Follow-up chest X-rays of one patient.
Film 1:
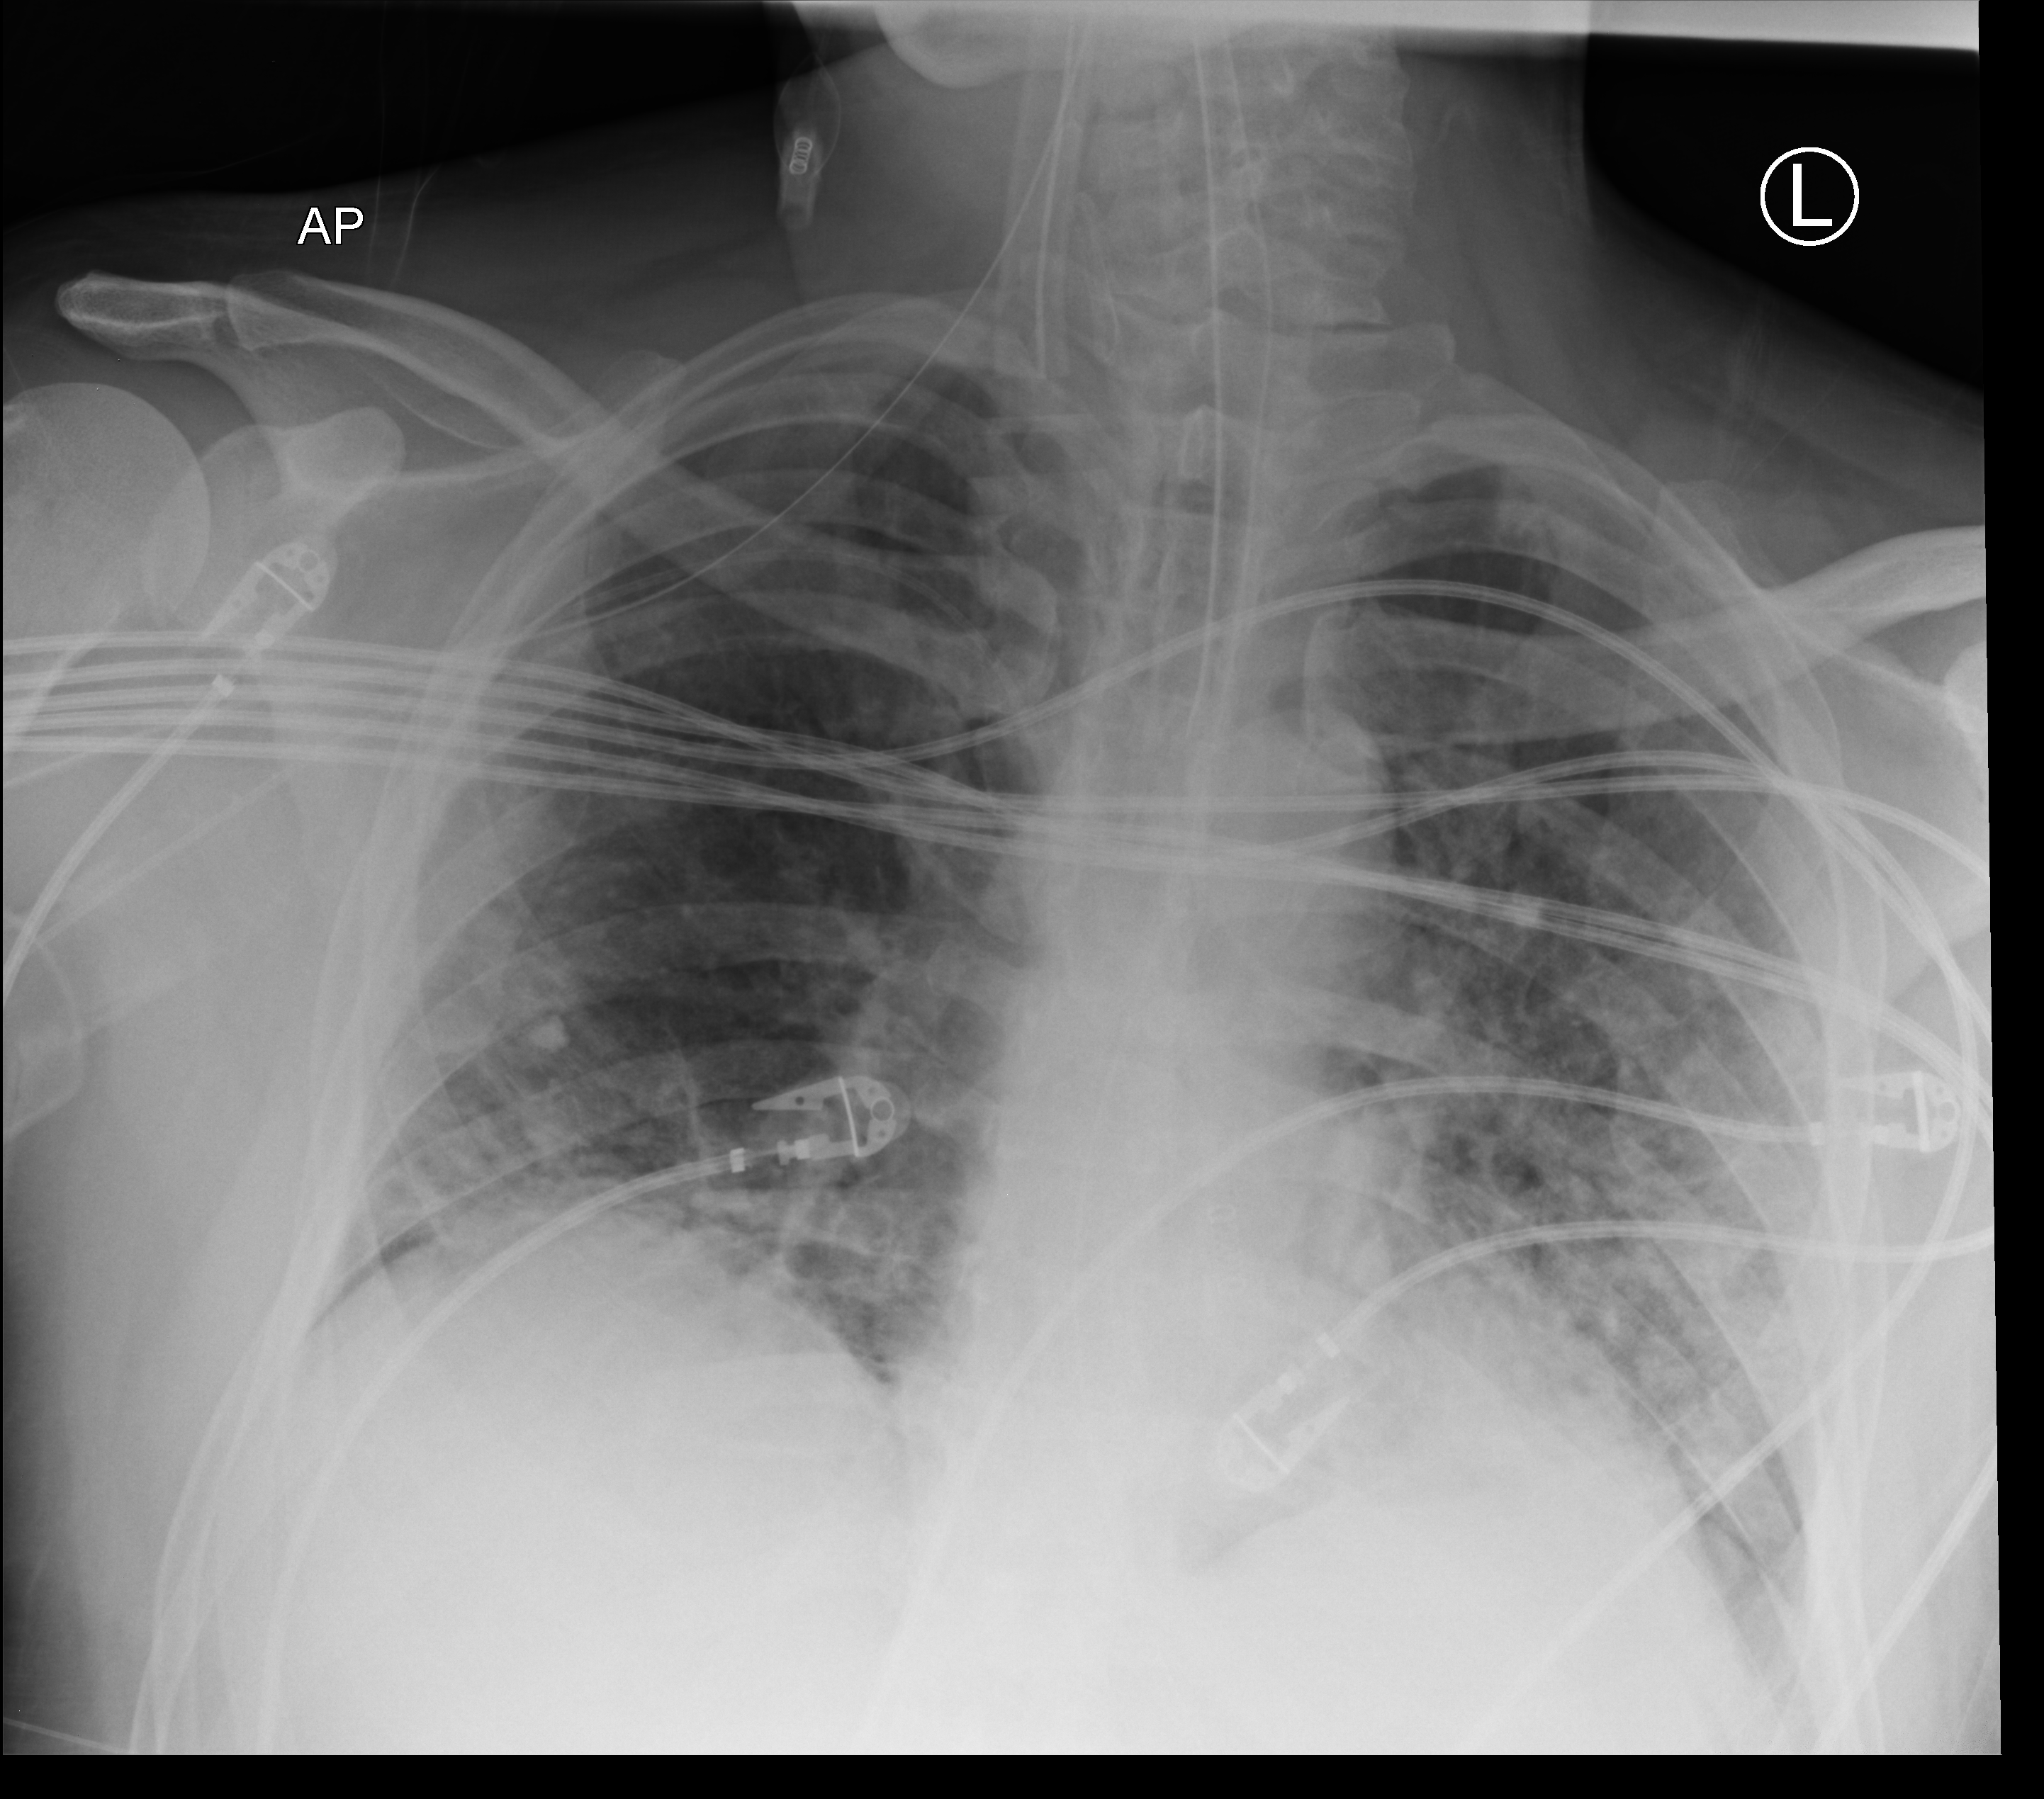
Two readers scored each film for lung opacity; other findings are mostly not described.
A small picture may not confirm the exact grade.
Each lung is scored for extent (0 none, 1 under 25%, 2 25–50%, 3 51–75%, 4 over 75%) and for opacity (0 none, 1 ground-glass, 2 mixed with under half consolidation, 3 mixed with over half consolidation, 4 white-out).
{"reads": [{"right_extent": 1, "right_opacity": 1, "left_extent": 2, "left_opacity": 2}, {"right_extent": 2, "right_opacity": 2, "left_extent": 3, "left_opacity": 3}]}
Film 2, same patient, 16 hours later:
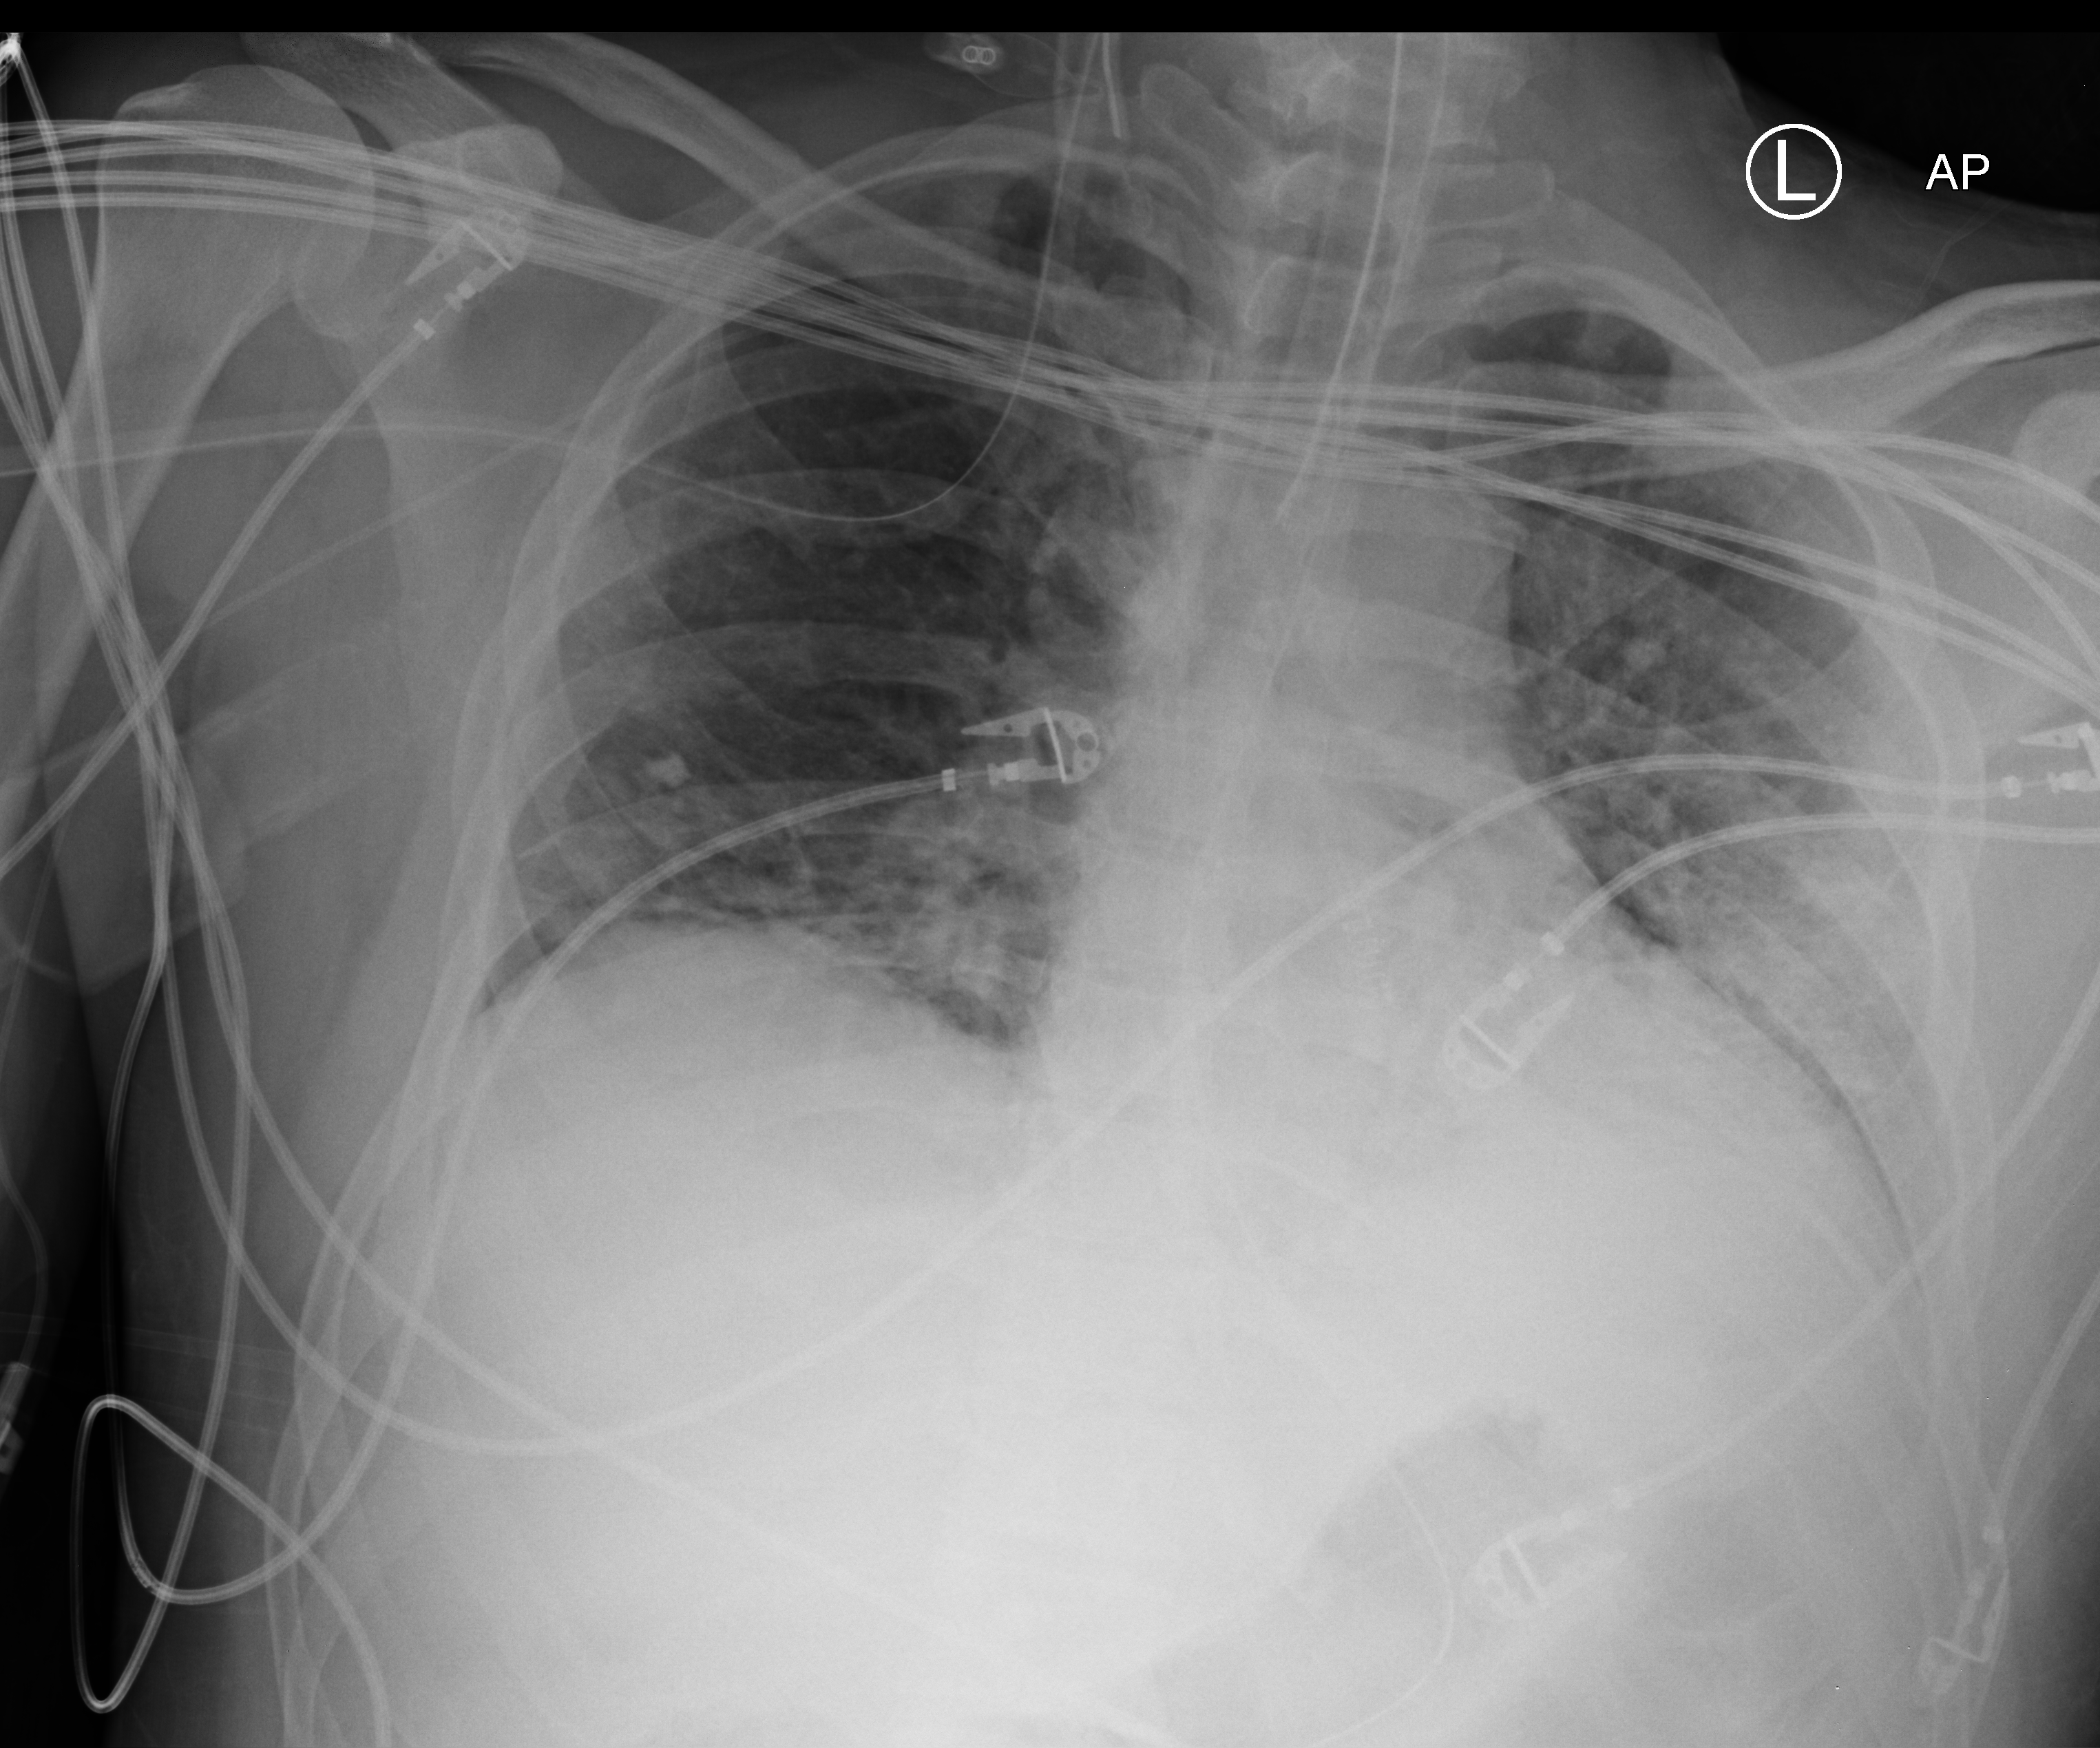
{"reads": [{"right_extent": 1, "right_opacity": 1, "left_extent": 3, "left_opacity": 2}, {"right_extent": 1, "right_opacity": 2, "left_extent": 3, "left_opacity": 3}]}
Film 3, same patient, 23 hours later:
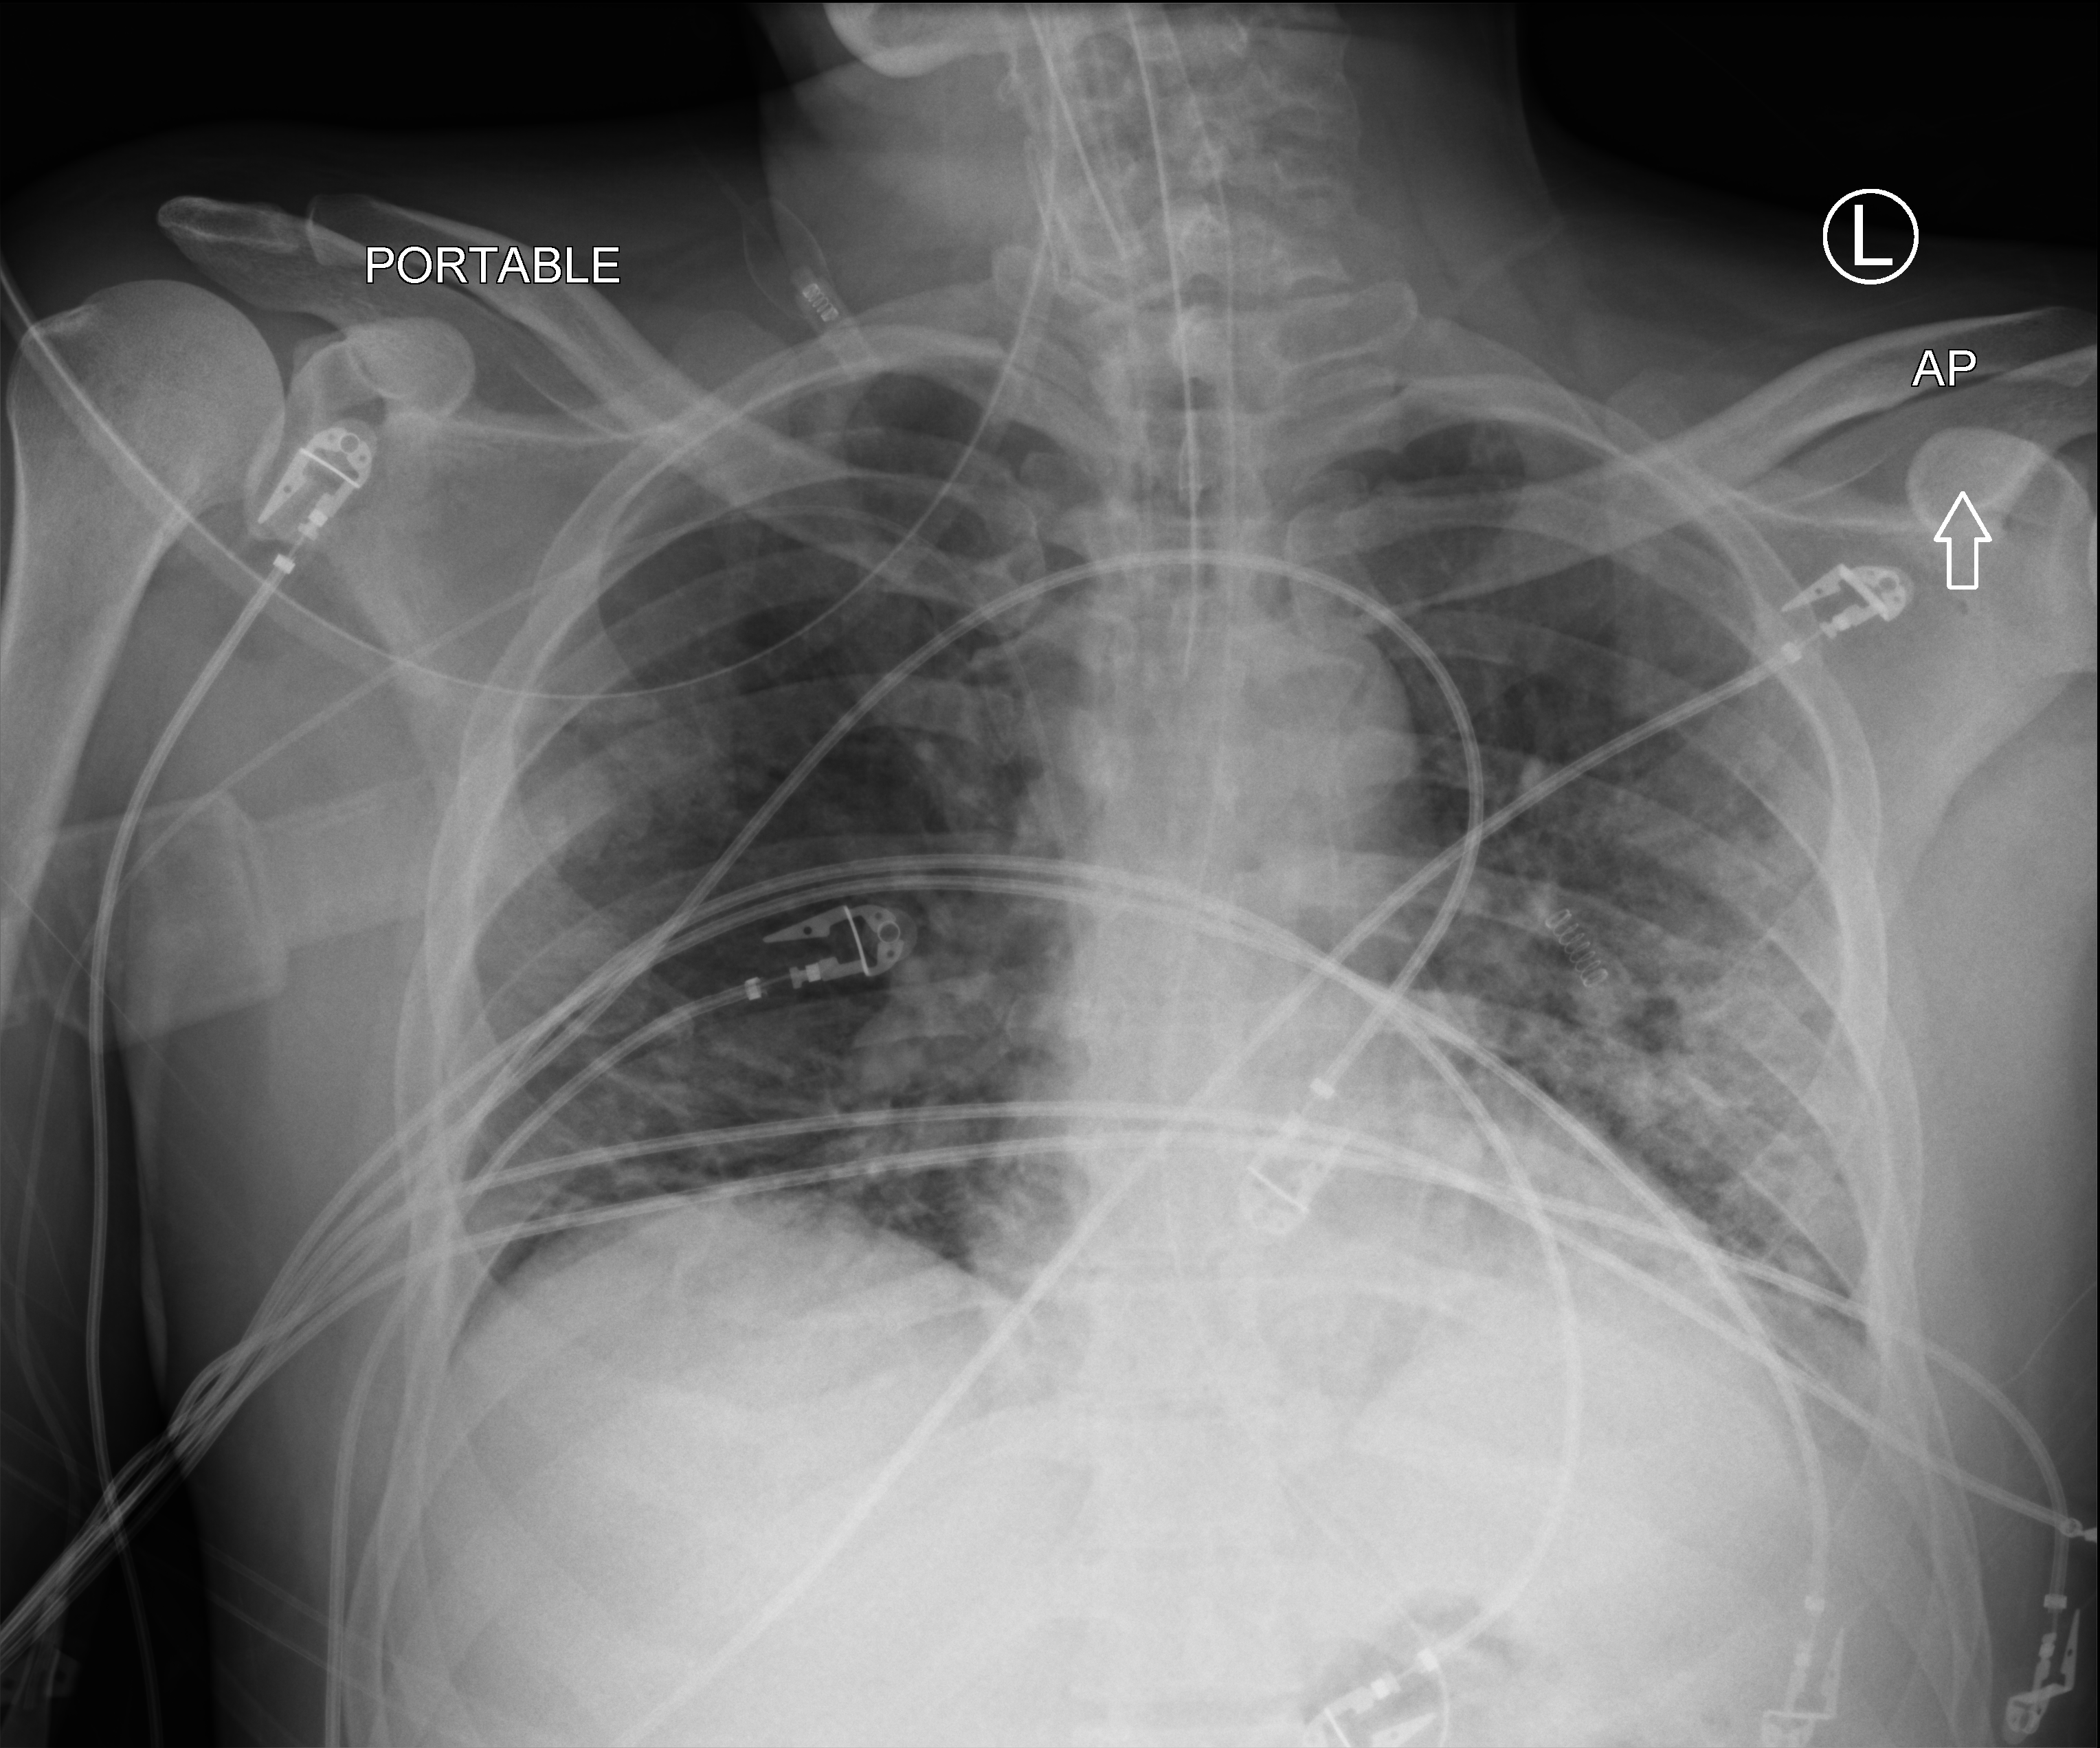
{"reads": [{"right_extent": 1, "right_opacity": 1, "left_extent": 3, "left_opacity": 1}, {"right_extent": 0, "right_opacity": 0, "left_extent": 3, "left_opacity": 2}]}
From the first film to the last, mean total extent fell from 4 to 3.5 of 8.